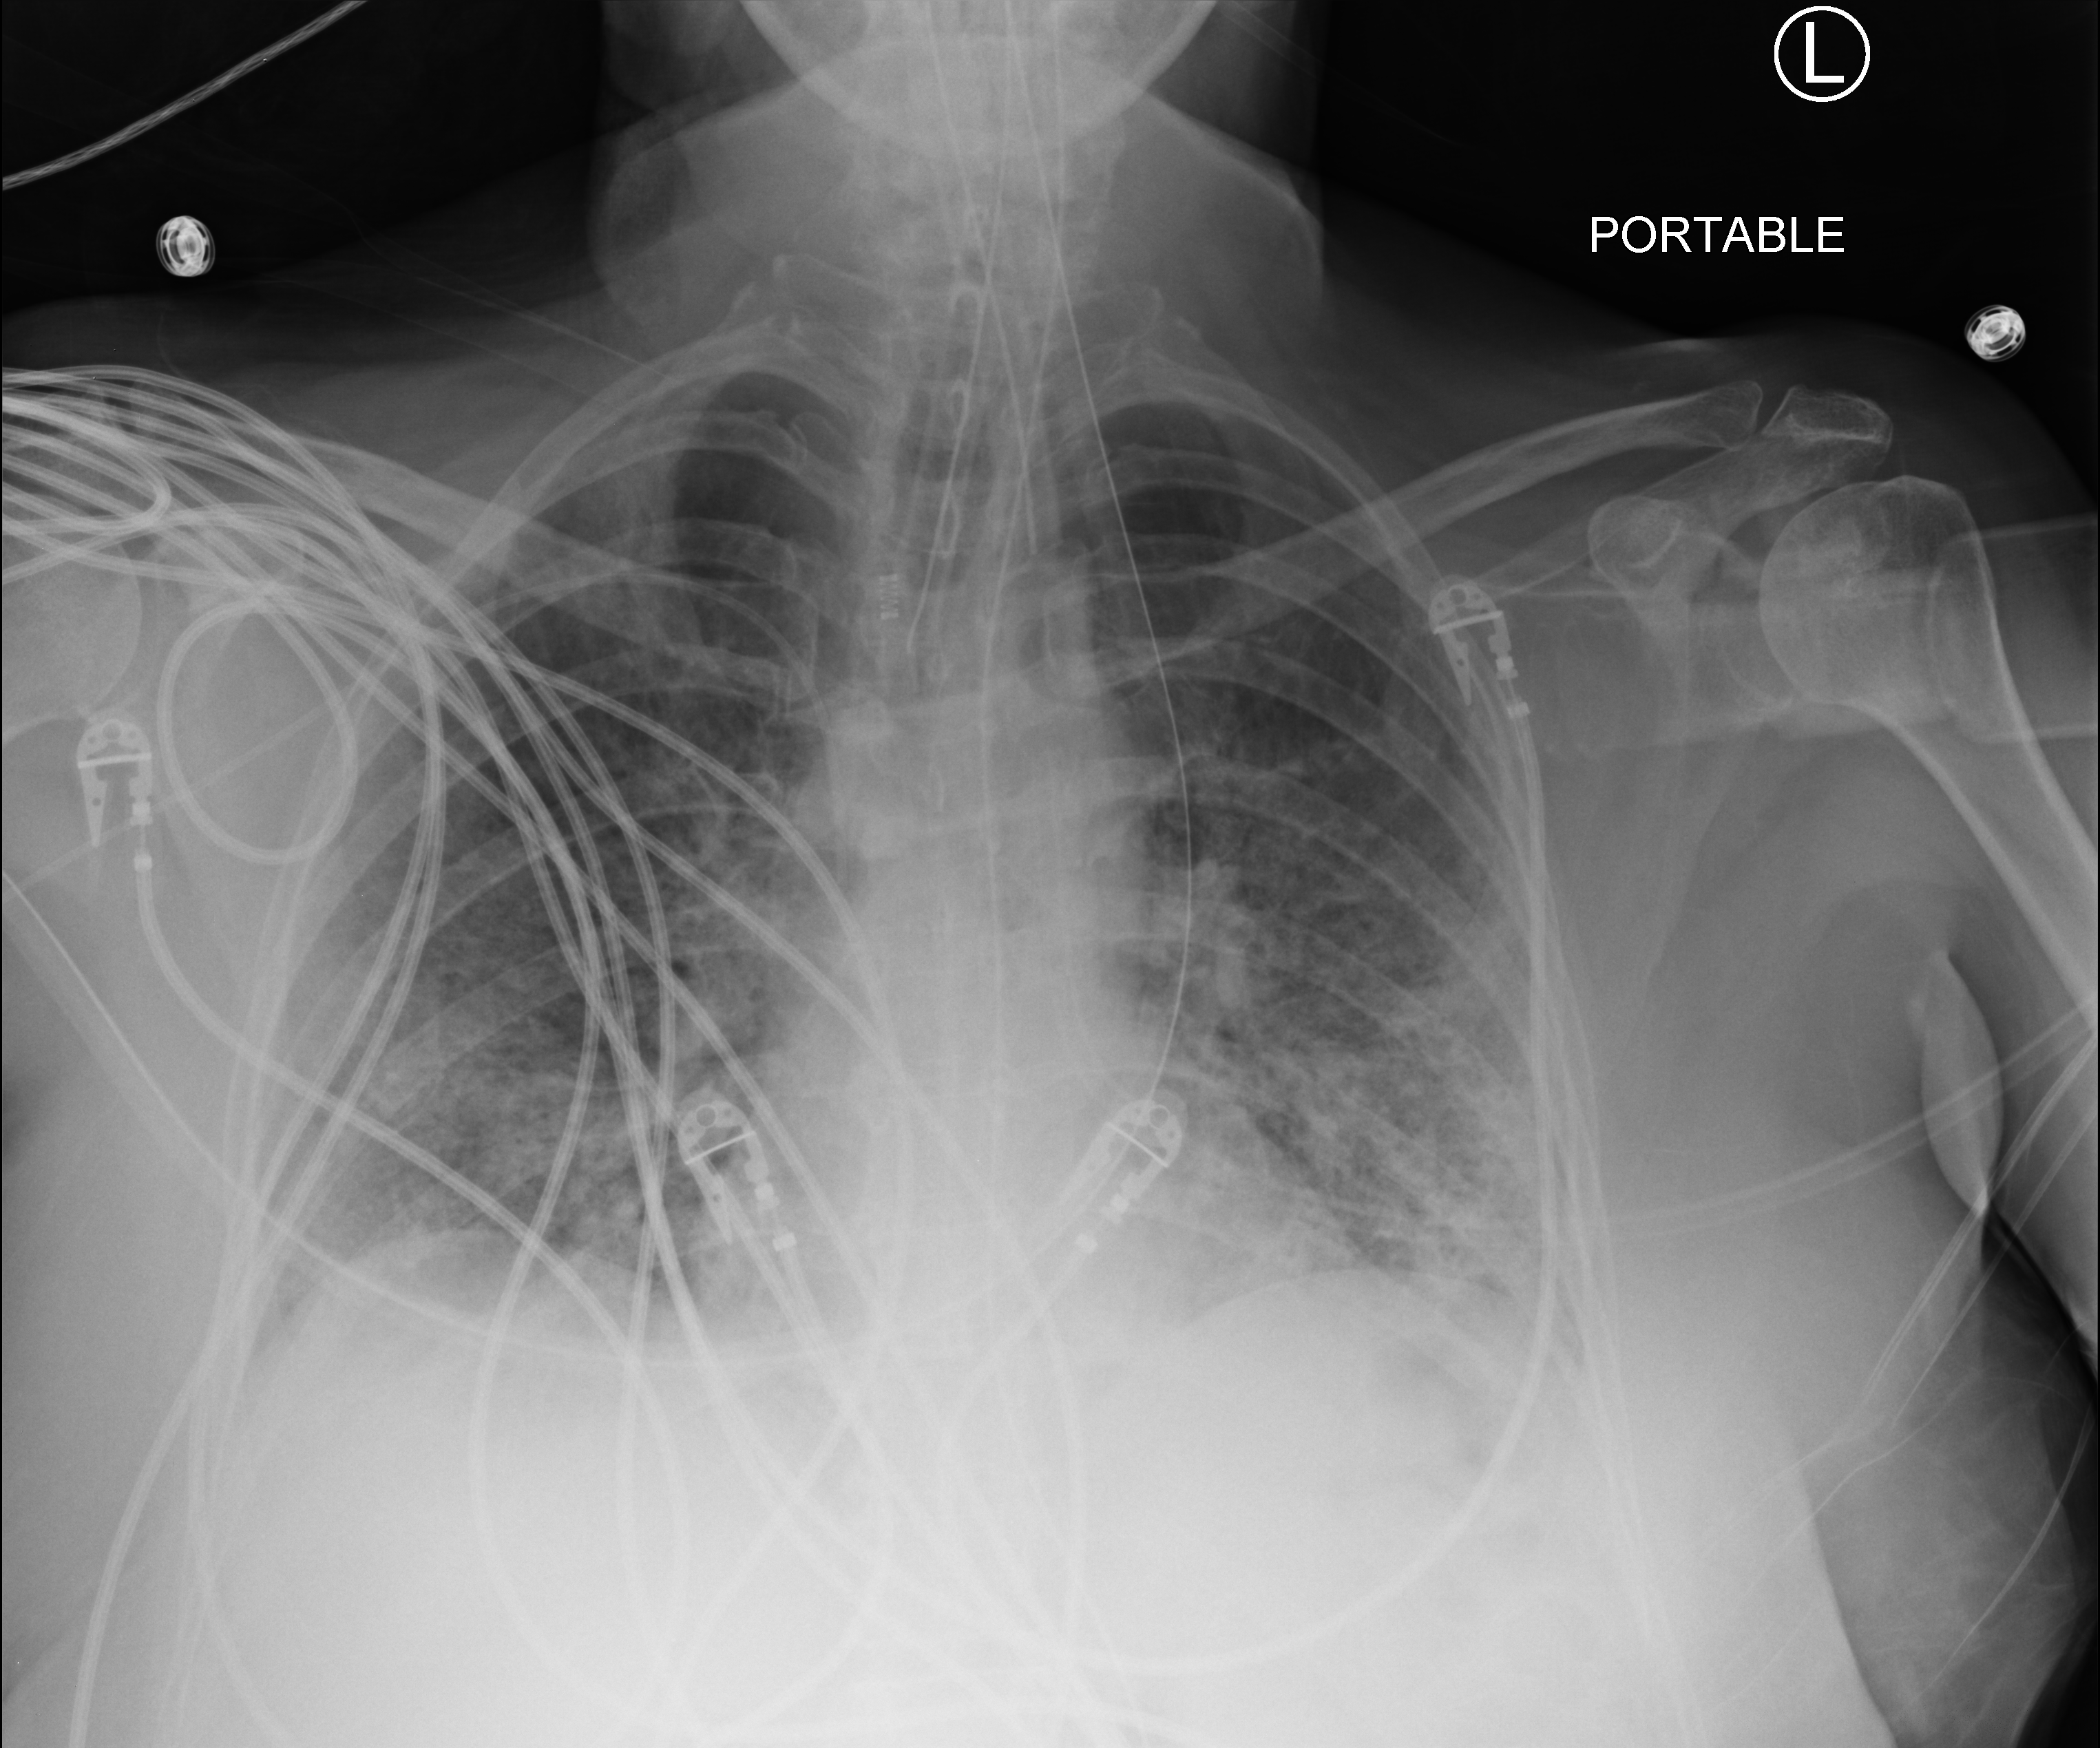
Frontal chest film.
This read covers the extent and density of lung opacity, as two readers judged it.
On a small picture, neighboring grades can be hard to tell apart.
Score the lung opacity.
Right lung: one reader saw ground-glass opacity, involving 25–50%; the other saw mixed opacity, mostly ground-glass, involving 25–50%. Left lung: one reader saw ground-glass opacity, involving 51–75%; the other saw mixed opacity, mostly ground-glass, involving 51–75%.